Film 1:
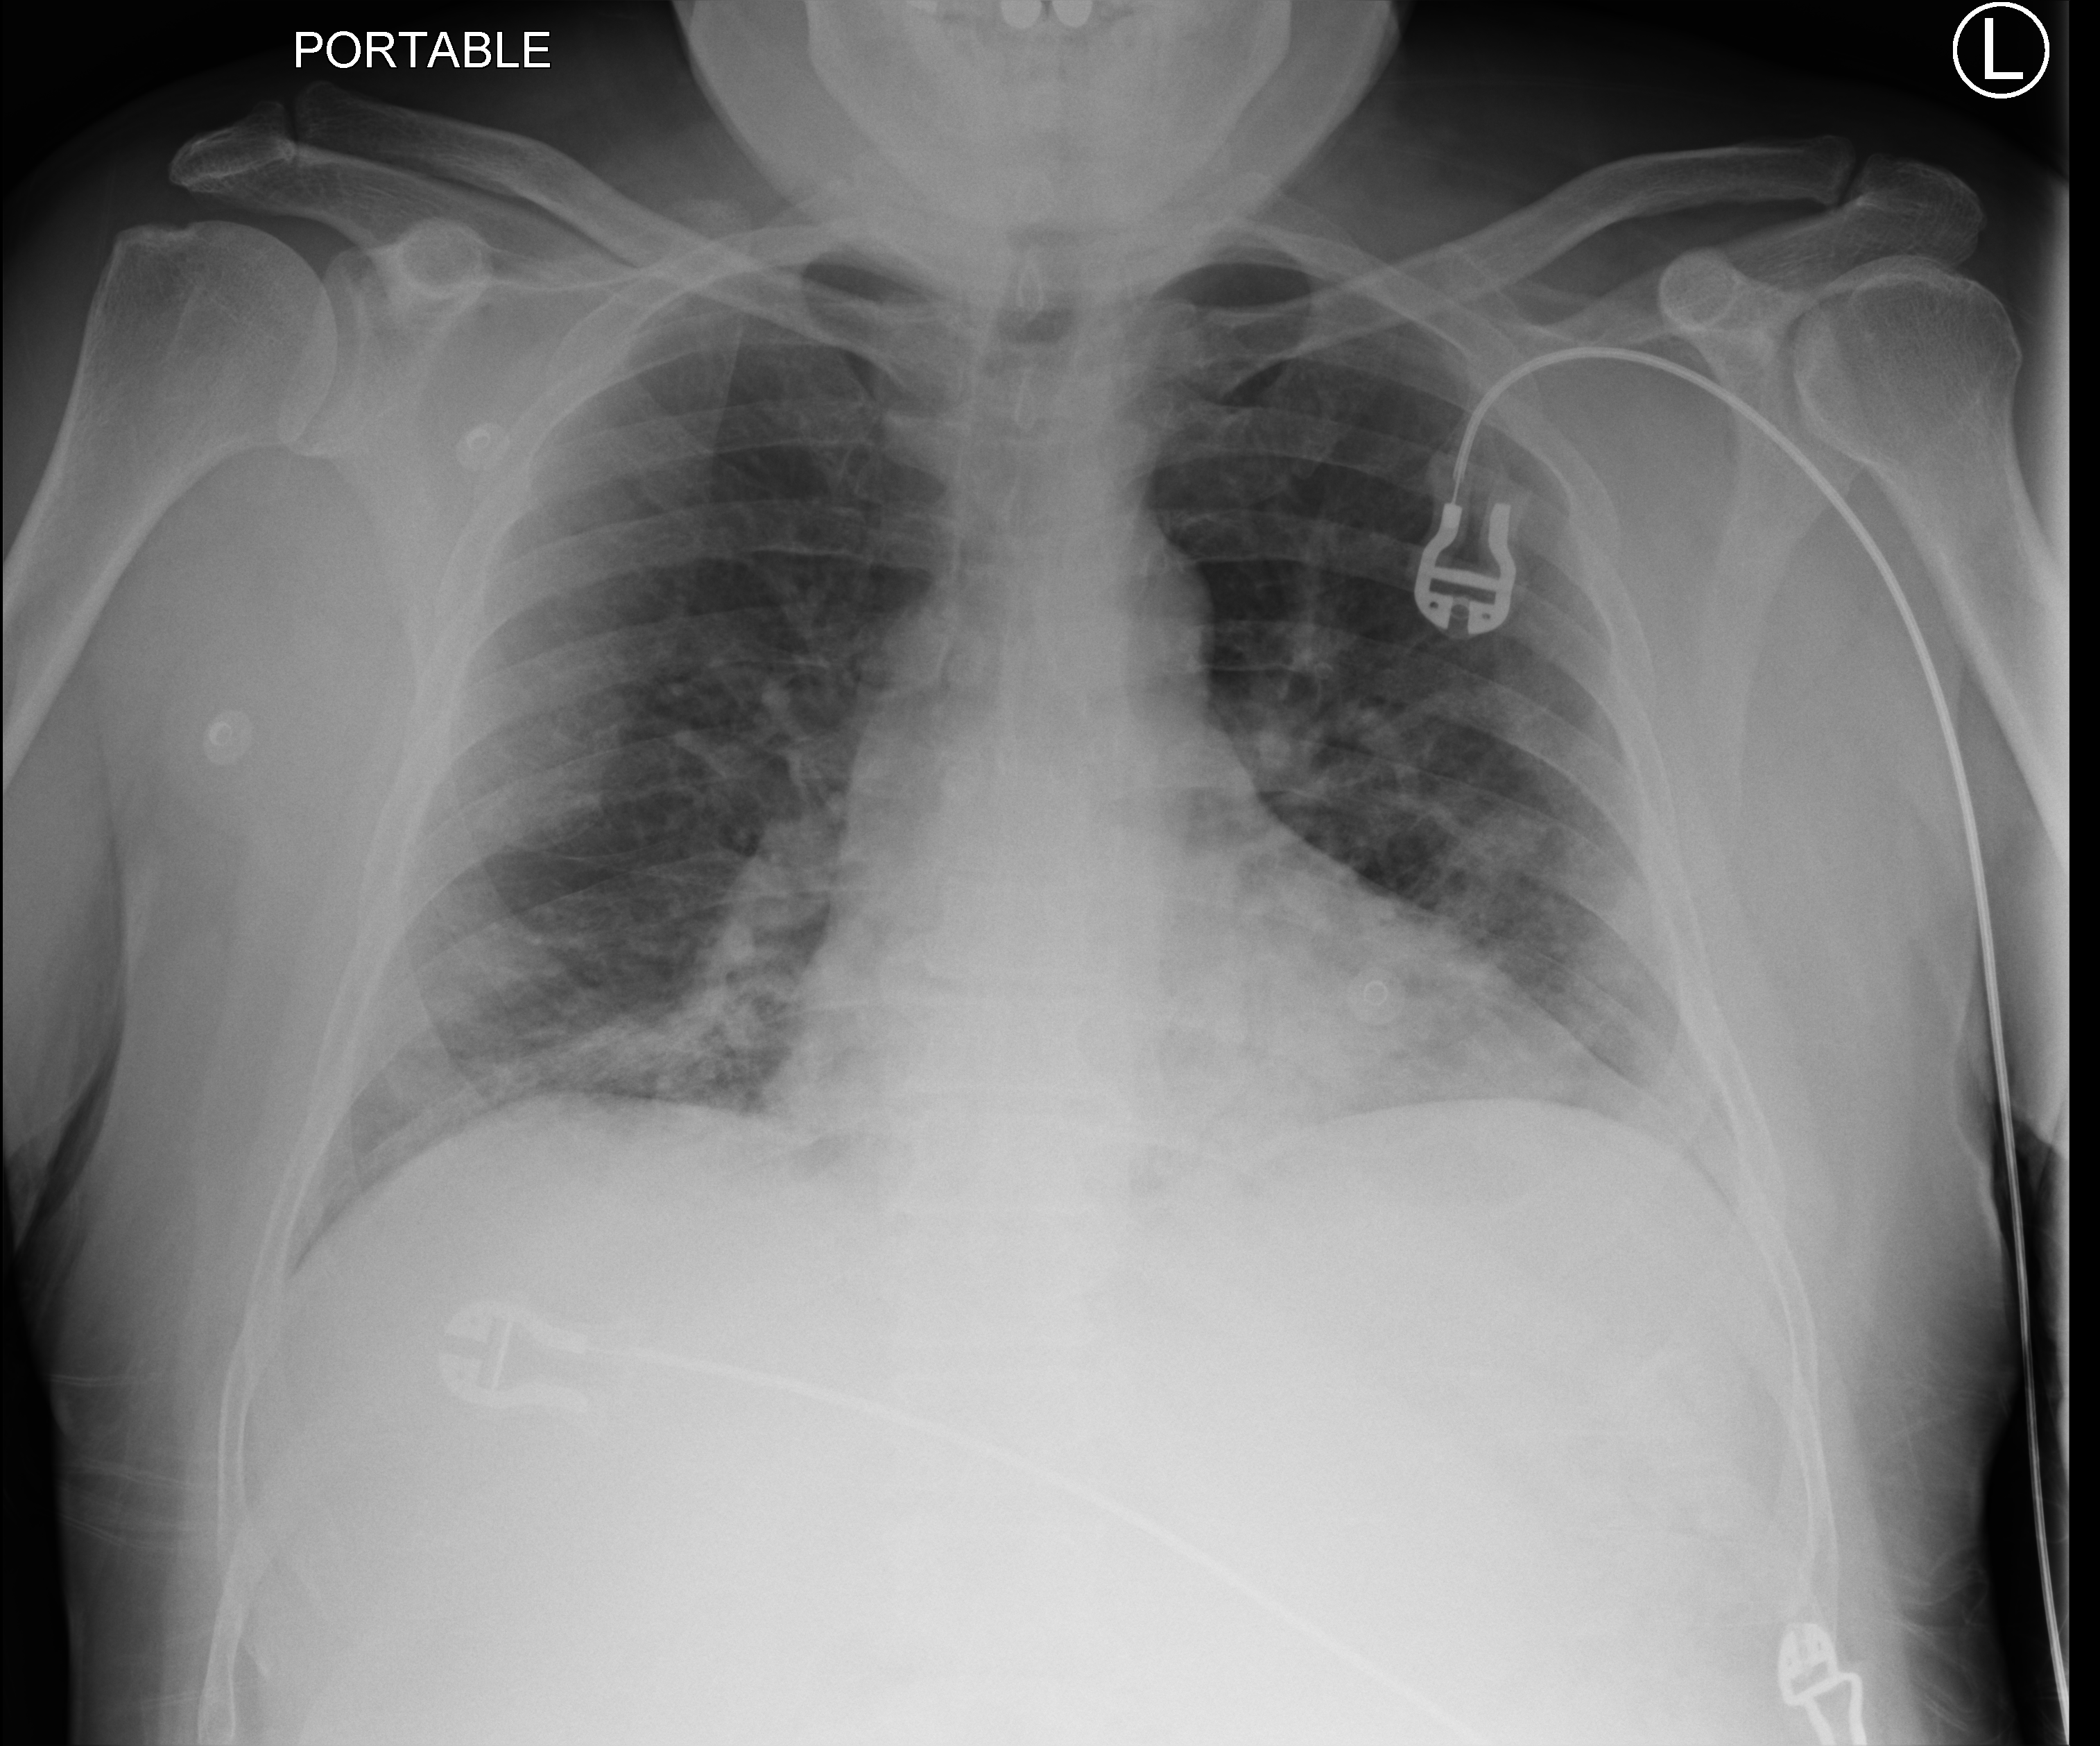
Chest X-ray, frontal view.
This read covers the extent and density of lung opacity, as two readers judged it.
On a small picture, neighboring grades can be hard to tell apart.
Right lung: ground-glass opacity, involving up to 50% (readers differ). Left lung: one reader saw ground-glass opacity, involving under 25%; the other saw mixed opacity, mostly ground-glass, involving 25–50%.
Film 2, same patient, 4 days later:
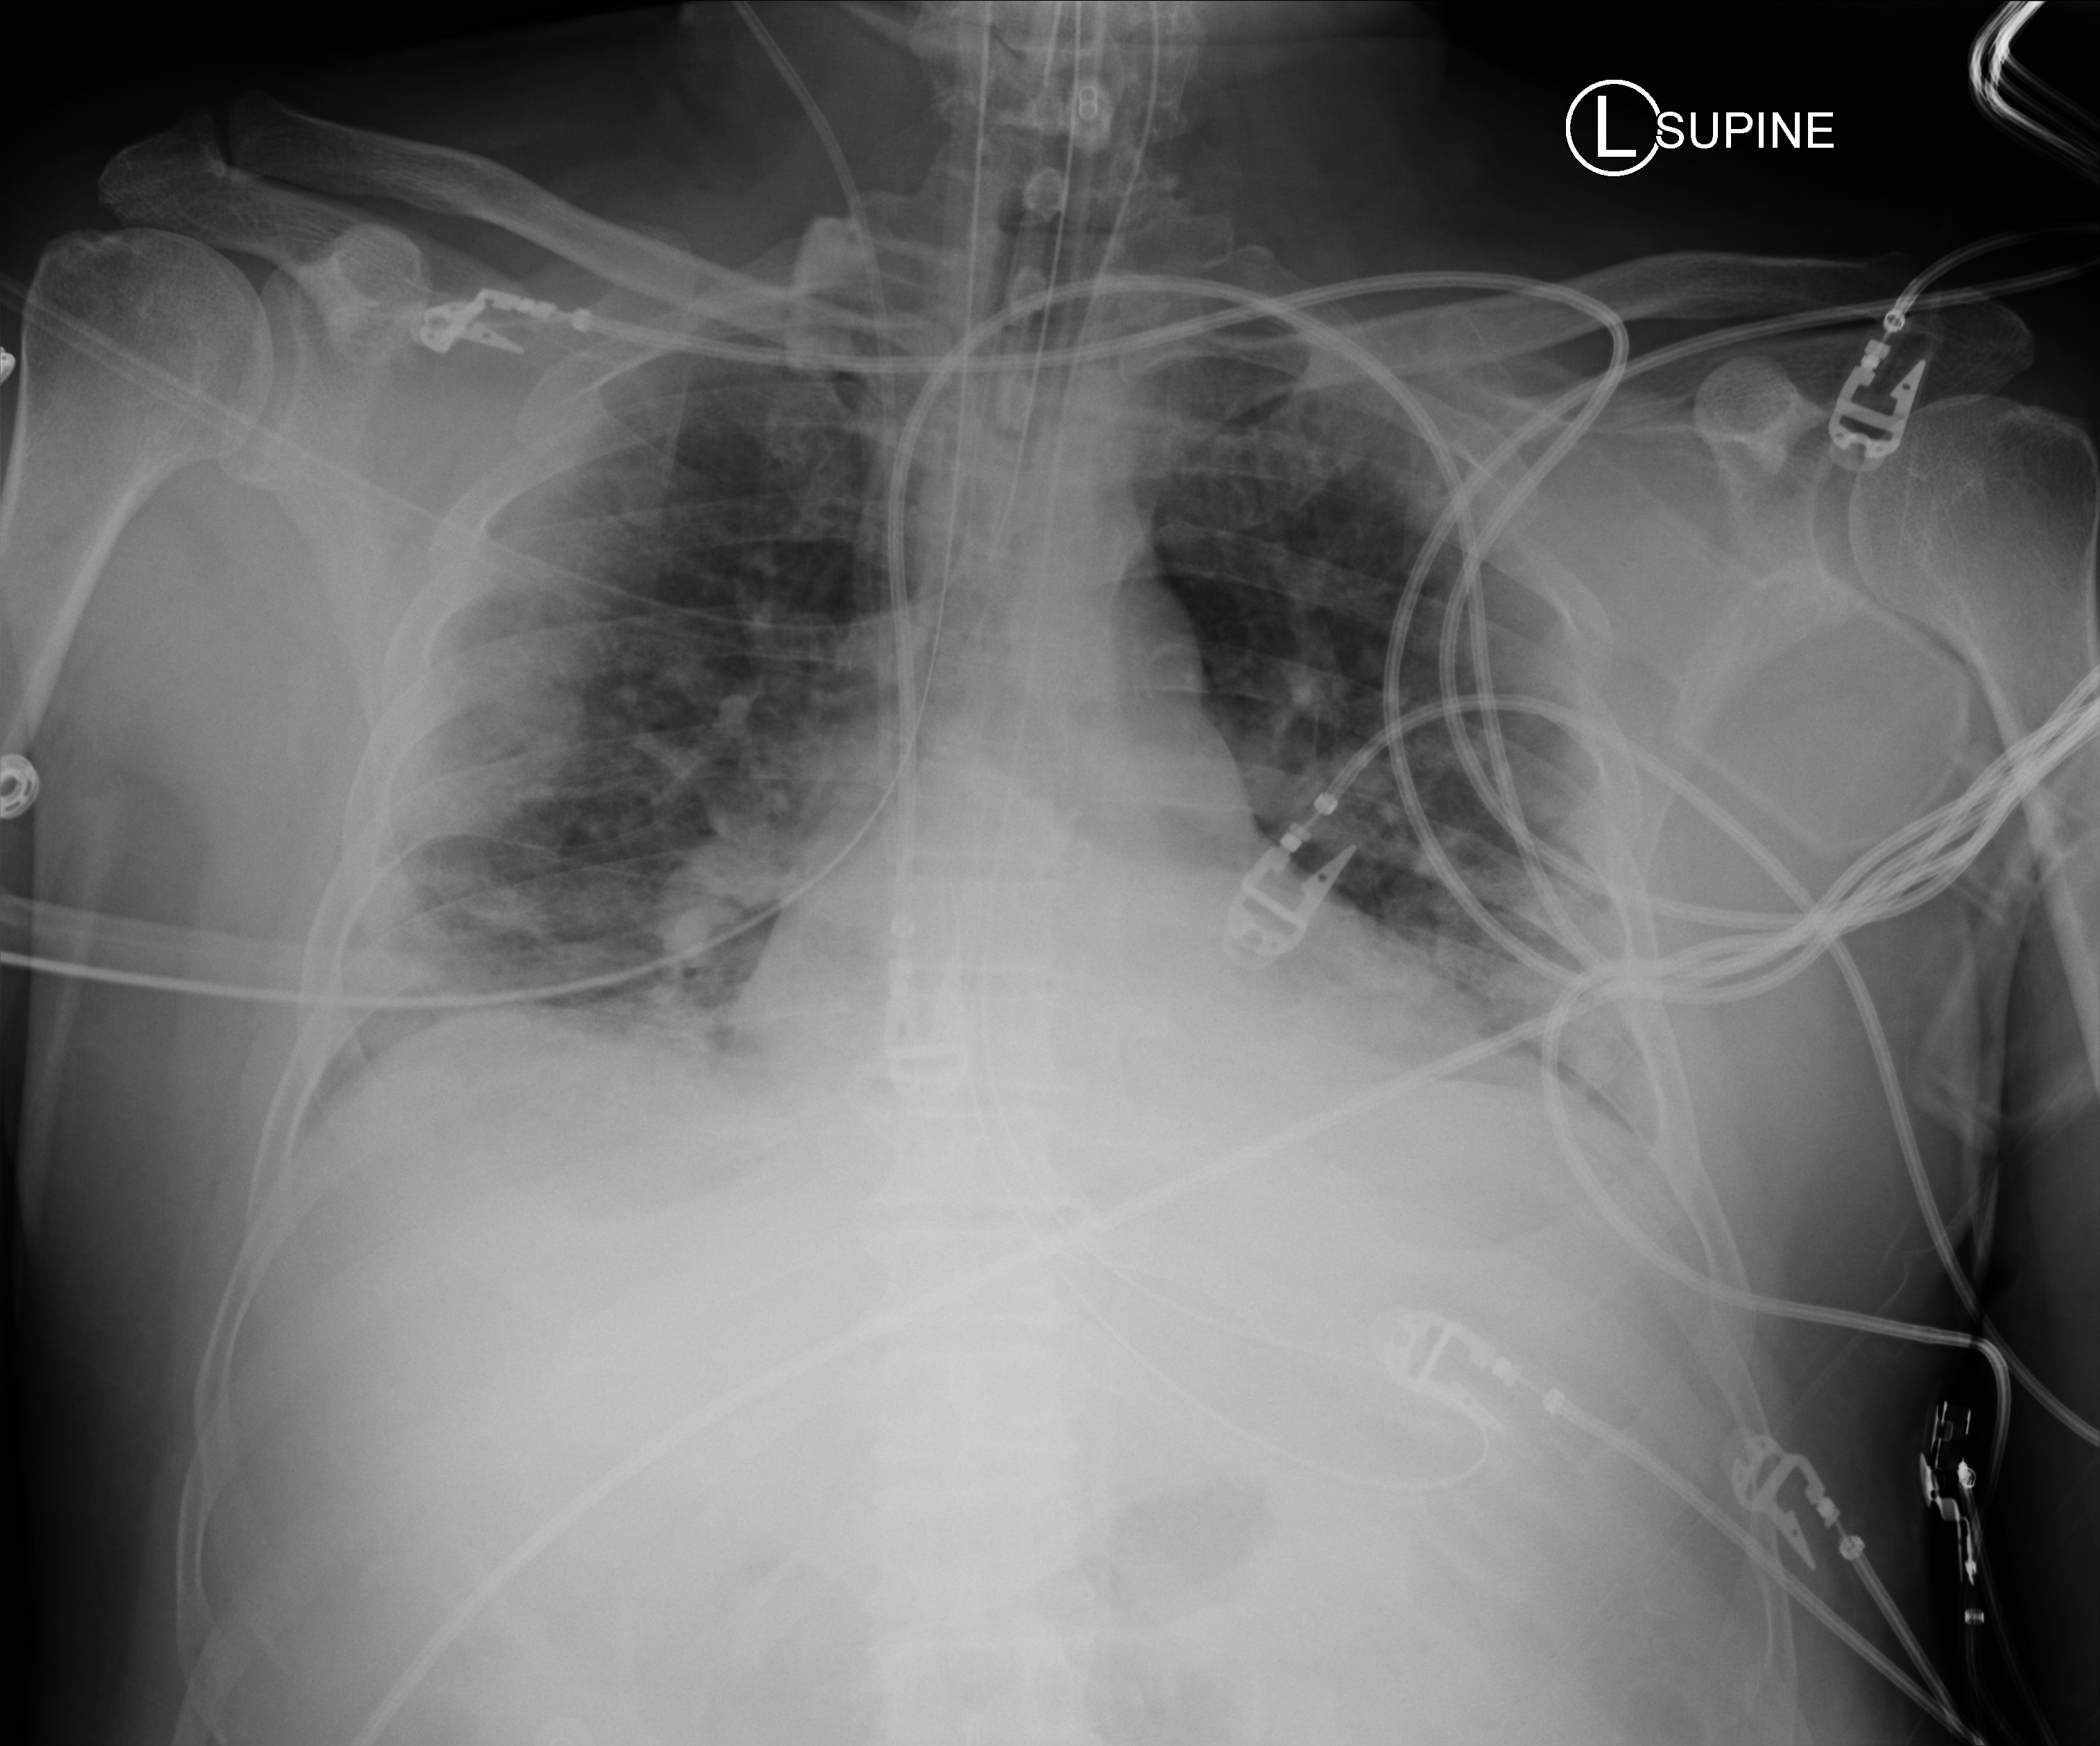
Right lung: one reader saw ground-glass opacity, involving 25–50%; the other saw mixed opacity, mostly ground-glass, involving 51–75%. Left lung: one reader saw ground-glass opacity, involving 25–50%; the other saw mixed opacity, mostly ground-glass, involving 51–75%.
From the first film to the last, mean total extent rose from 3 to 5 of 8.